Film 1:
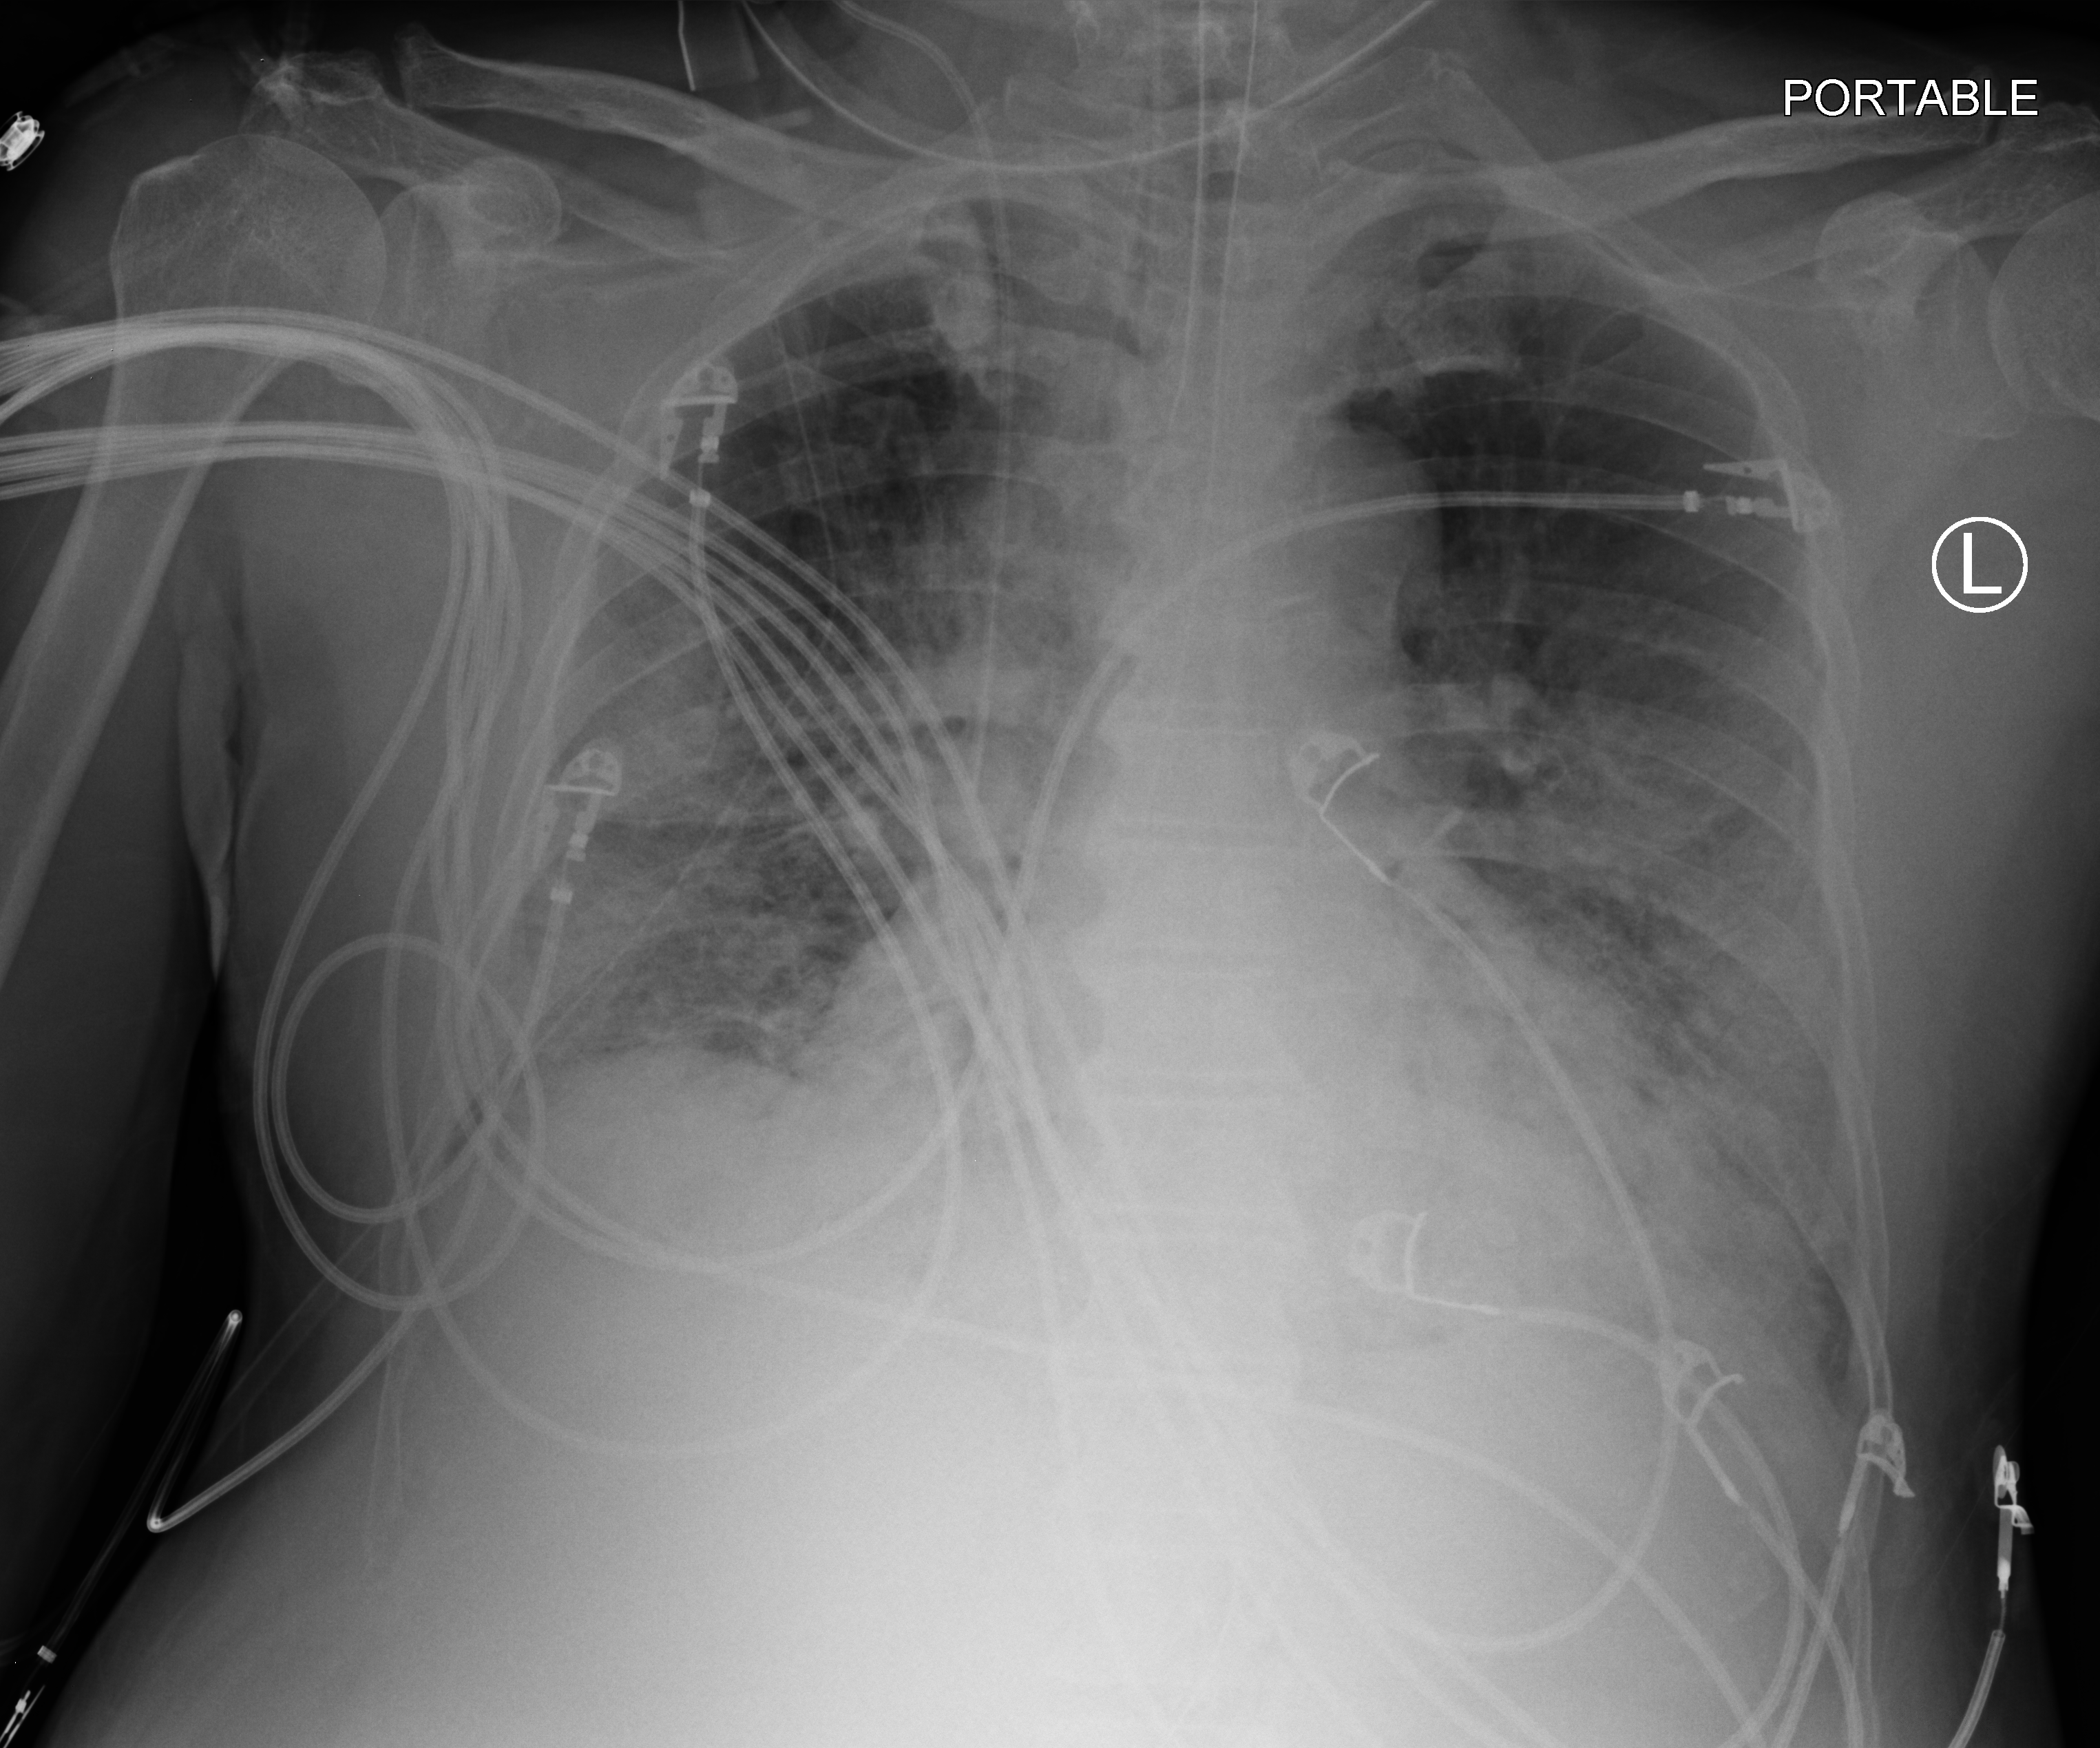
Frontal chest radiograph.
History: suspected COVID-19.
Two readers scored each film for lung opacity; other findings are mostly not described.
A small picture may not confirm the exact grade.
Right lung: mixed opacity, mostly ground-glass, involving 51–75%. Left lung: mixed opacity, mostly ground-glass, involving 51–75%.
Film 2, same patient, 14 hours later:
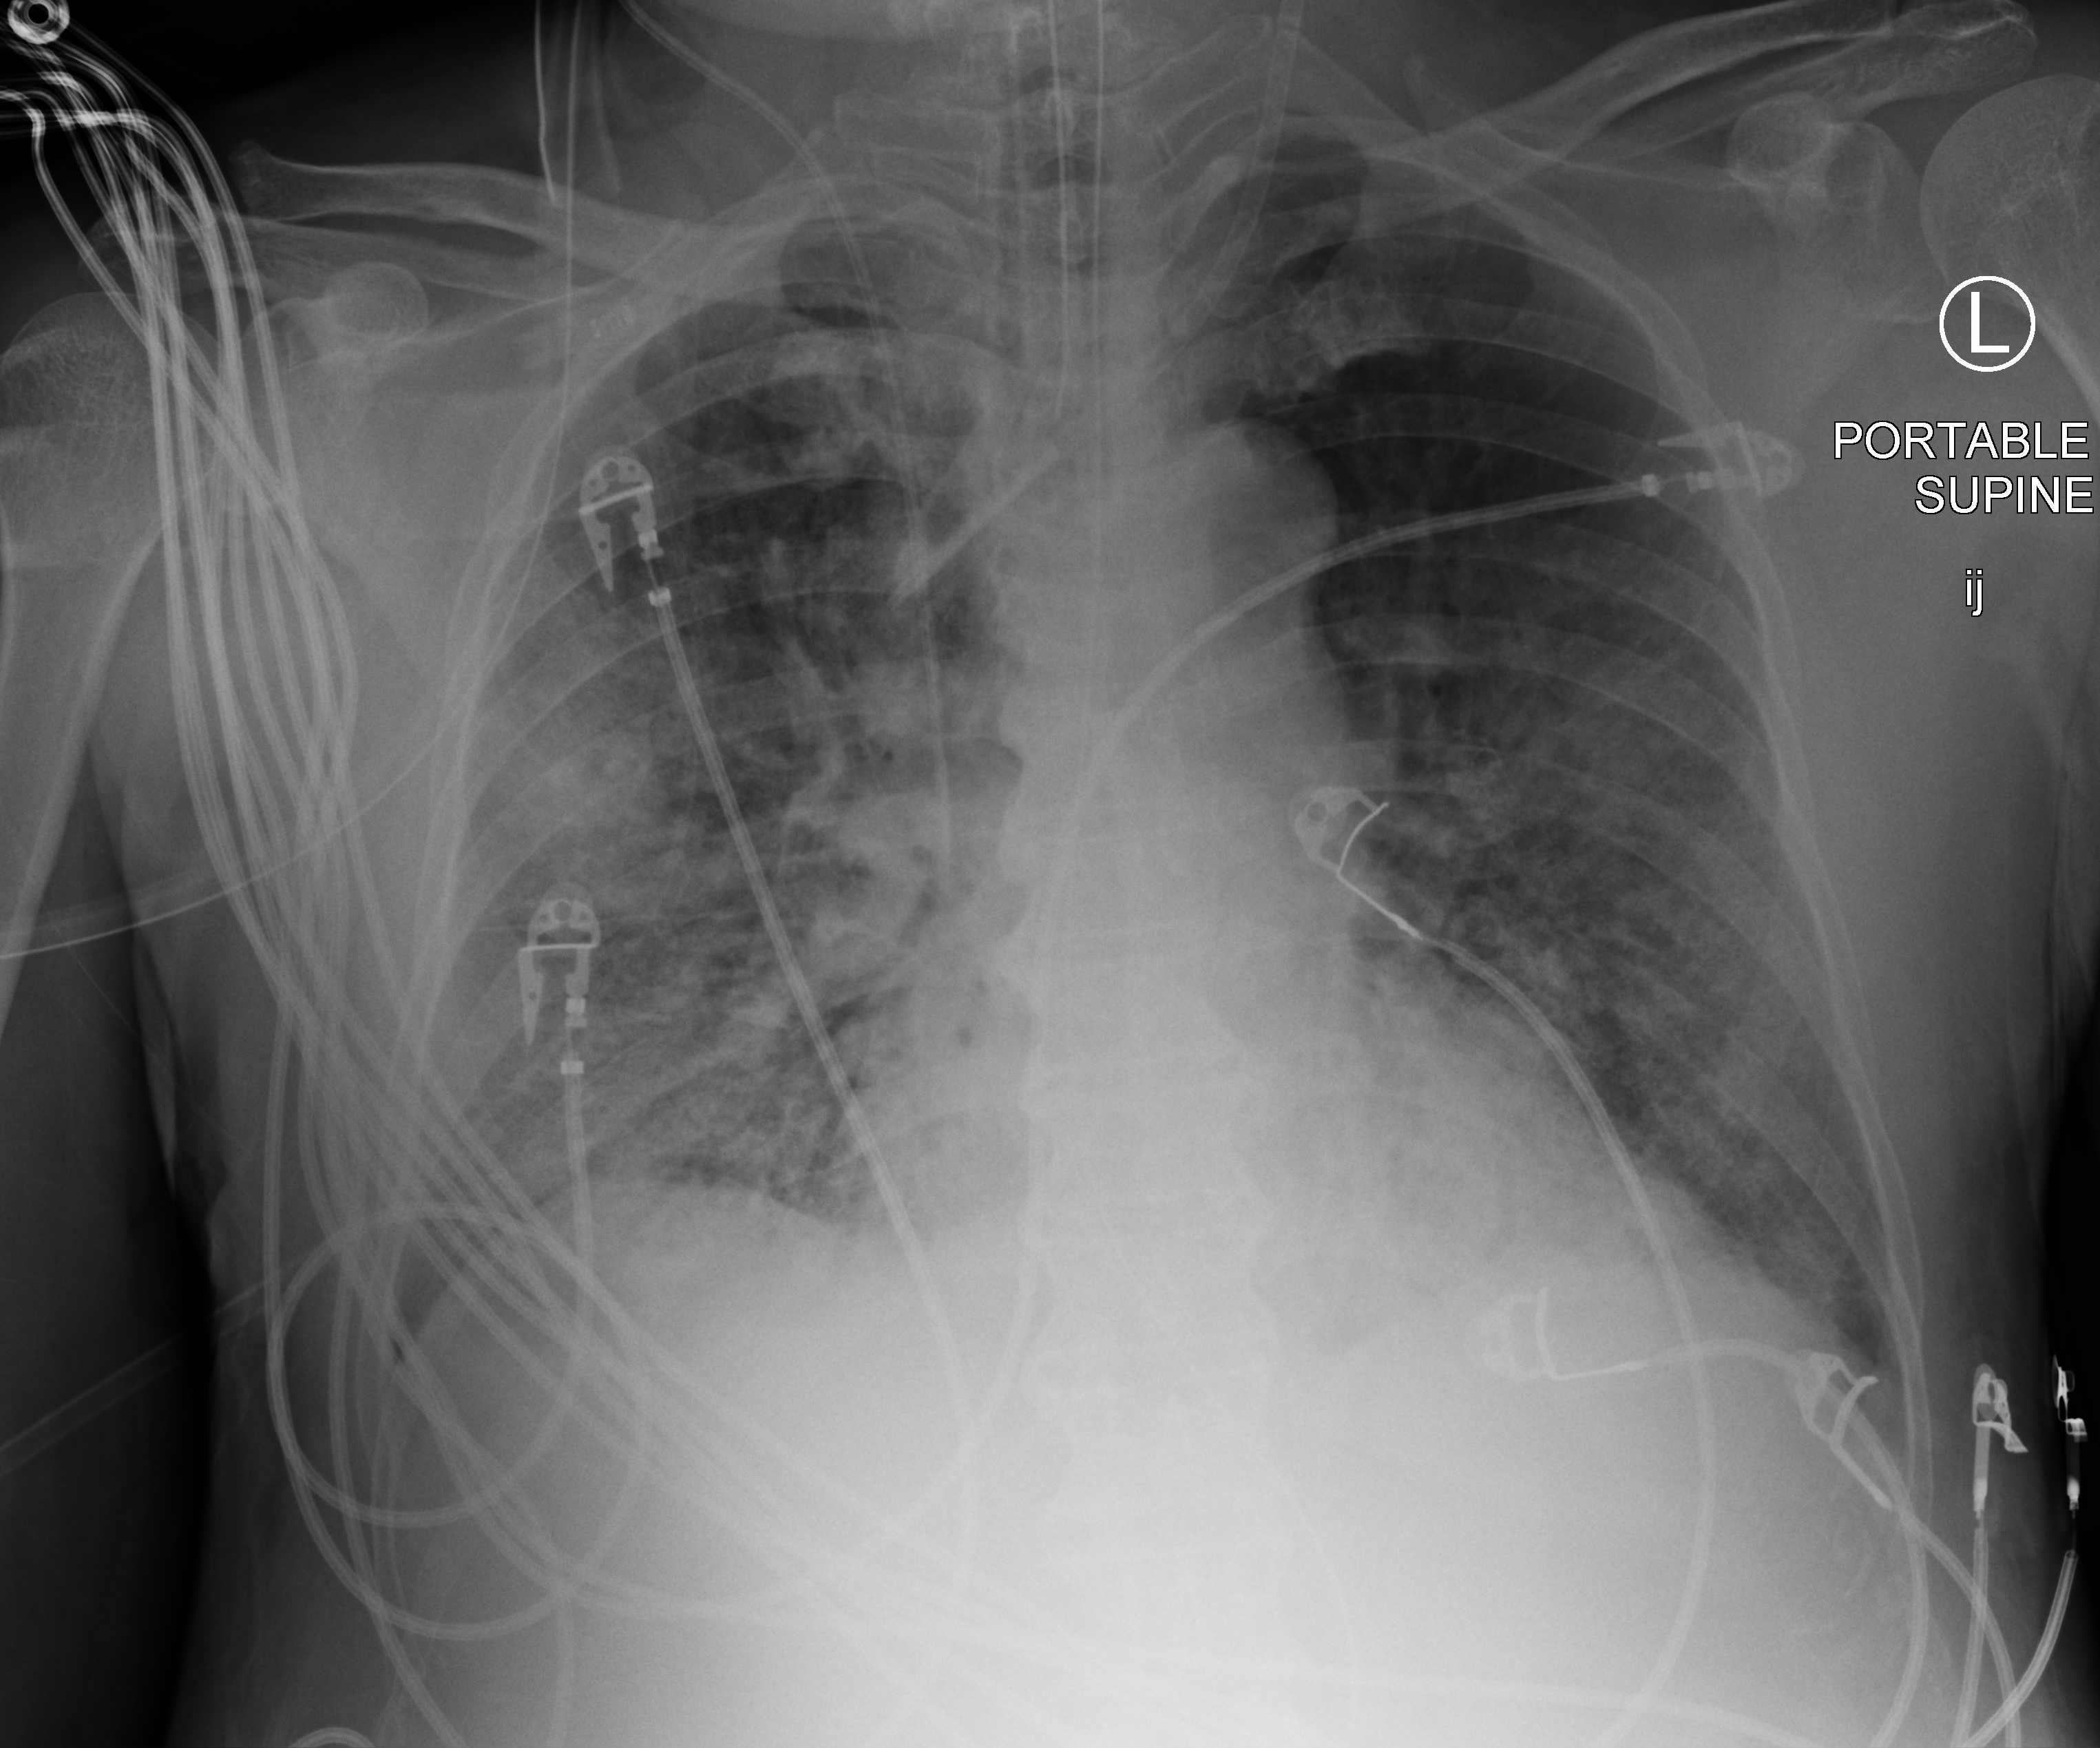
Right lung: mixed opacity, mostly ground-glass, involving 51–100% (readers differ). Left lung: mixed opacity, mostly ground-glass, involving 51–75%.
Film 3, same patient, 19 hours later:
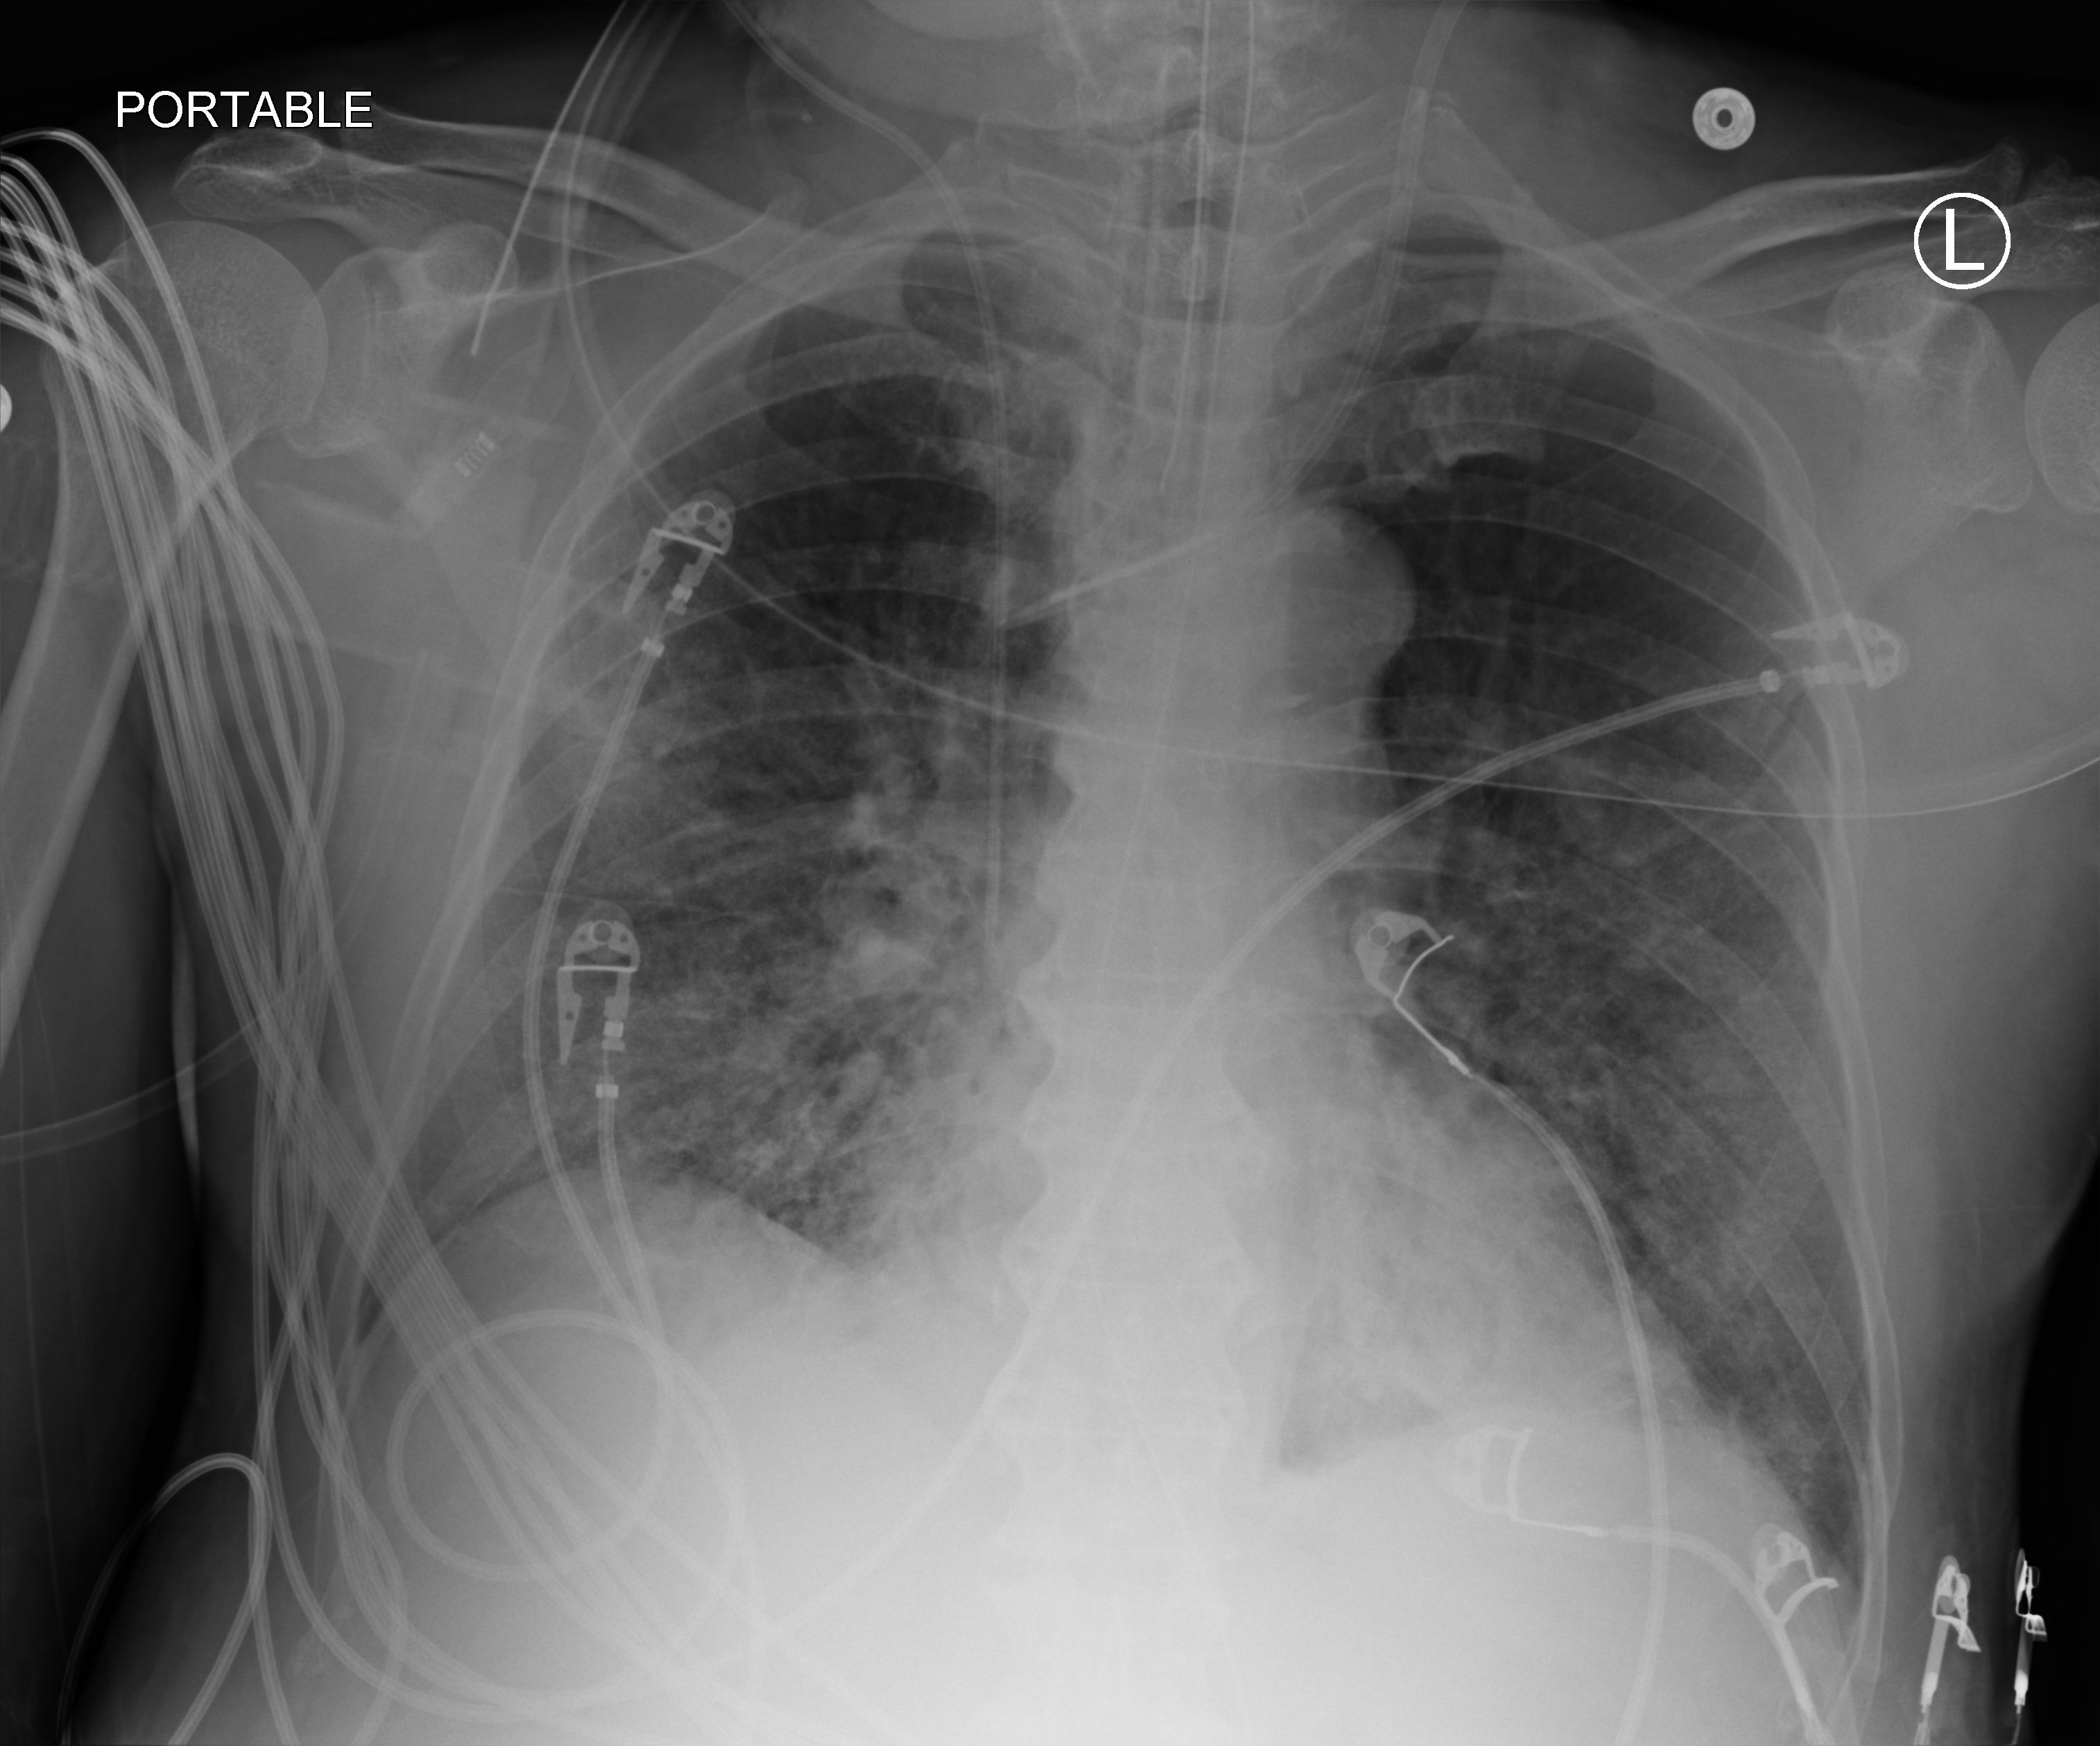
Right lung: mixed opacity, mostly ground-glass, involving 51–75%. Left lung: mixed opacity, mostly ground-glass, involving 25–75% (readers differ).
From the first film to the last, mean total extent fell from 6 to 5.5 of 8.